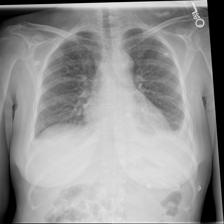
Frontal chest film.
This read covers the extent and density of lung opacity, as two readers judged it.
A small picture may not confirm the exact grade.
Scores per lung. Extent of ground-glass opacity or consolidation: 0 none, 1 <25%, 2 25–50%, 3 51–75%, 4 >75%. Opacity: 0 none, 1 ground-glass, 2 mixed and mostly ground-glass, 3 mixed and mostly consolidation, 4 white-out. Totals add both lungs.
{"reads": [{"right_extent": 0, "right_opacity": 0, "left_extent": 0, "left_opacity": 0}, {"right_extent": 0, "right_opacity": 0, "left_extent": 0, "left_opacity": 0}]}